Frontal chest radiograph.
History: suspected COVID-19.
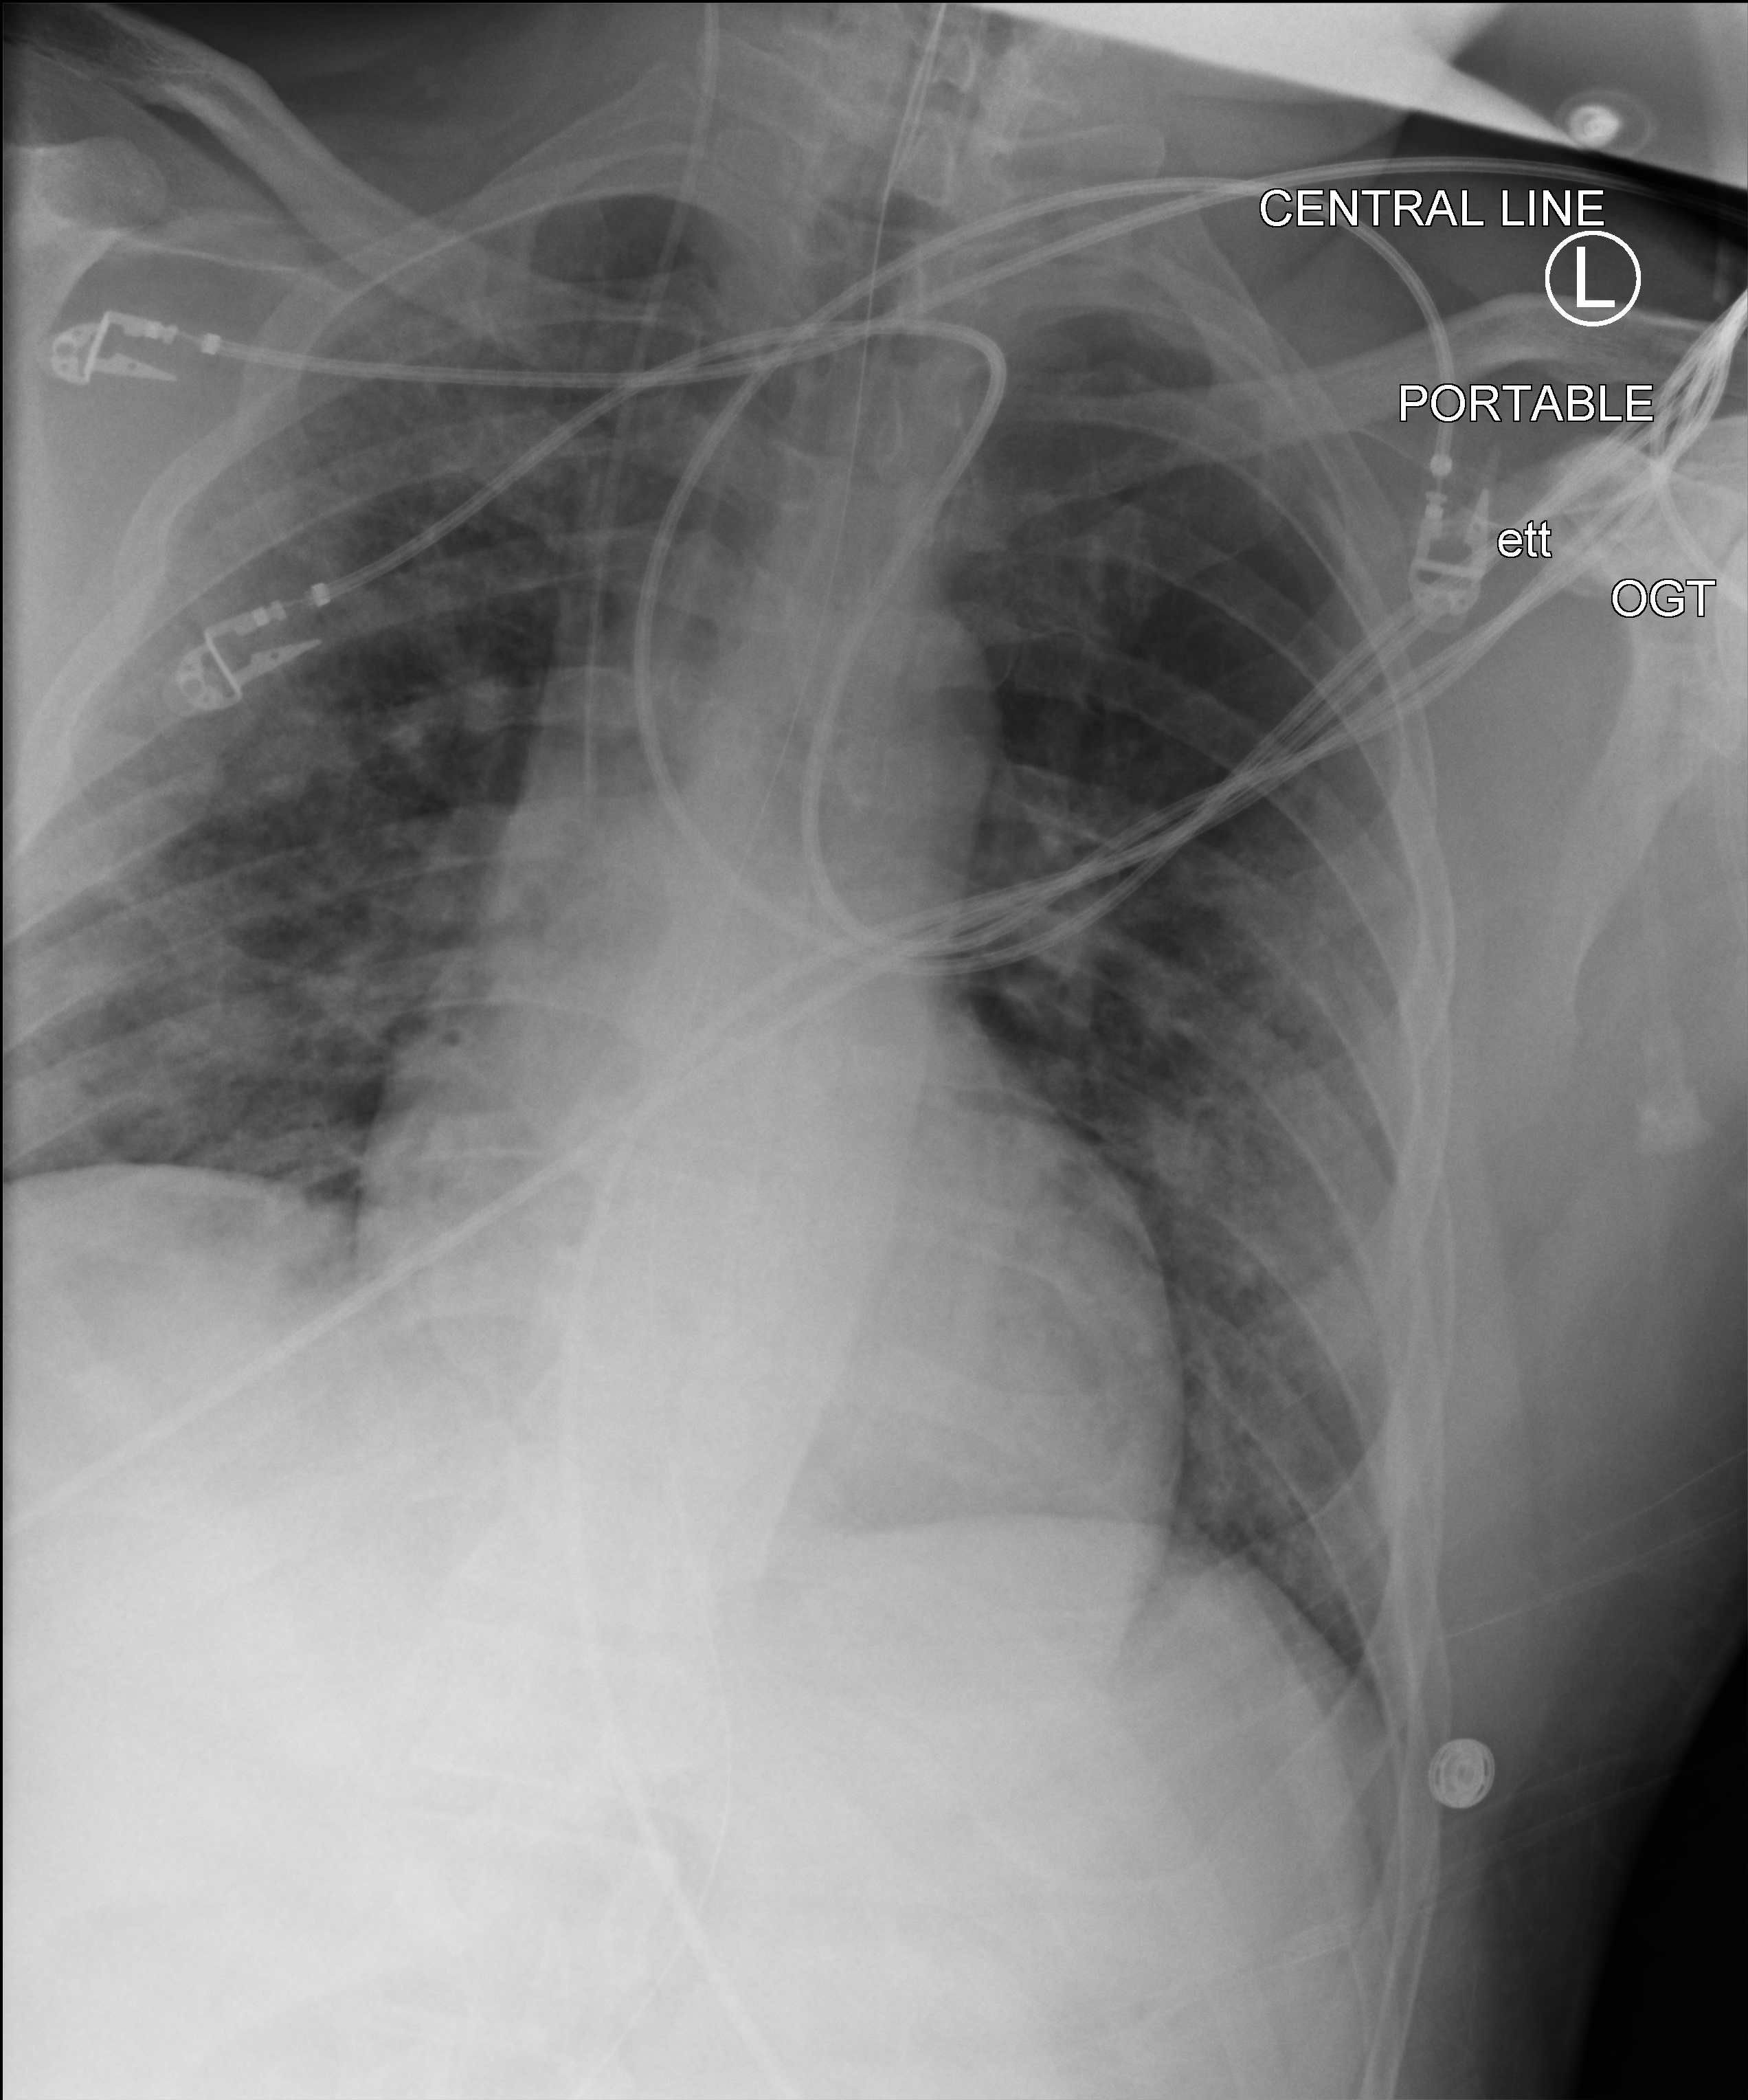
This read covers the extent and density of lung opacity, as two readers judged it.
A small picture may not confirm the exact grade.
Right lung: ground-glass opacity, involving 51–75%. Left lung: ground-glass opacity, involving 25–50%.